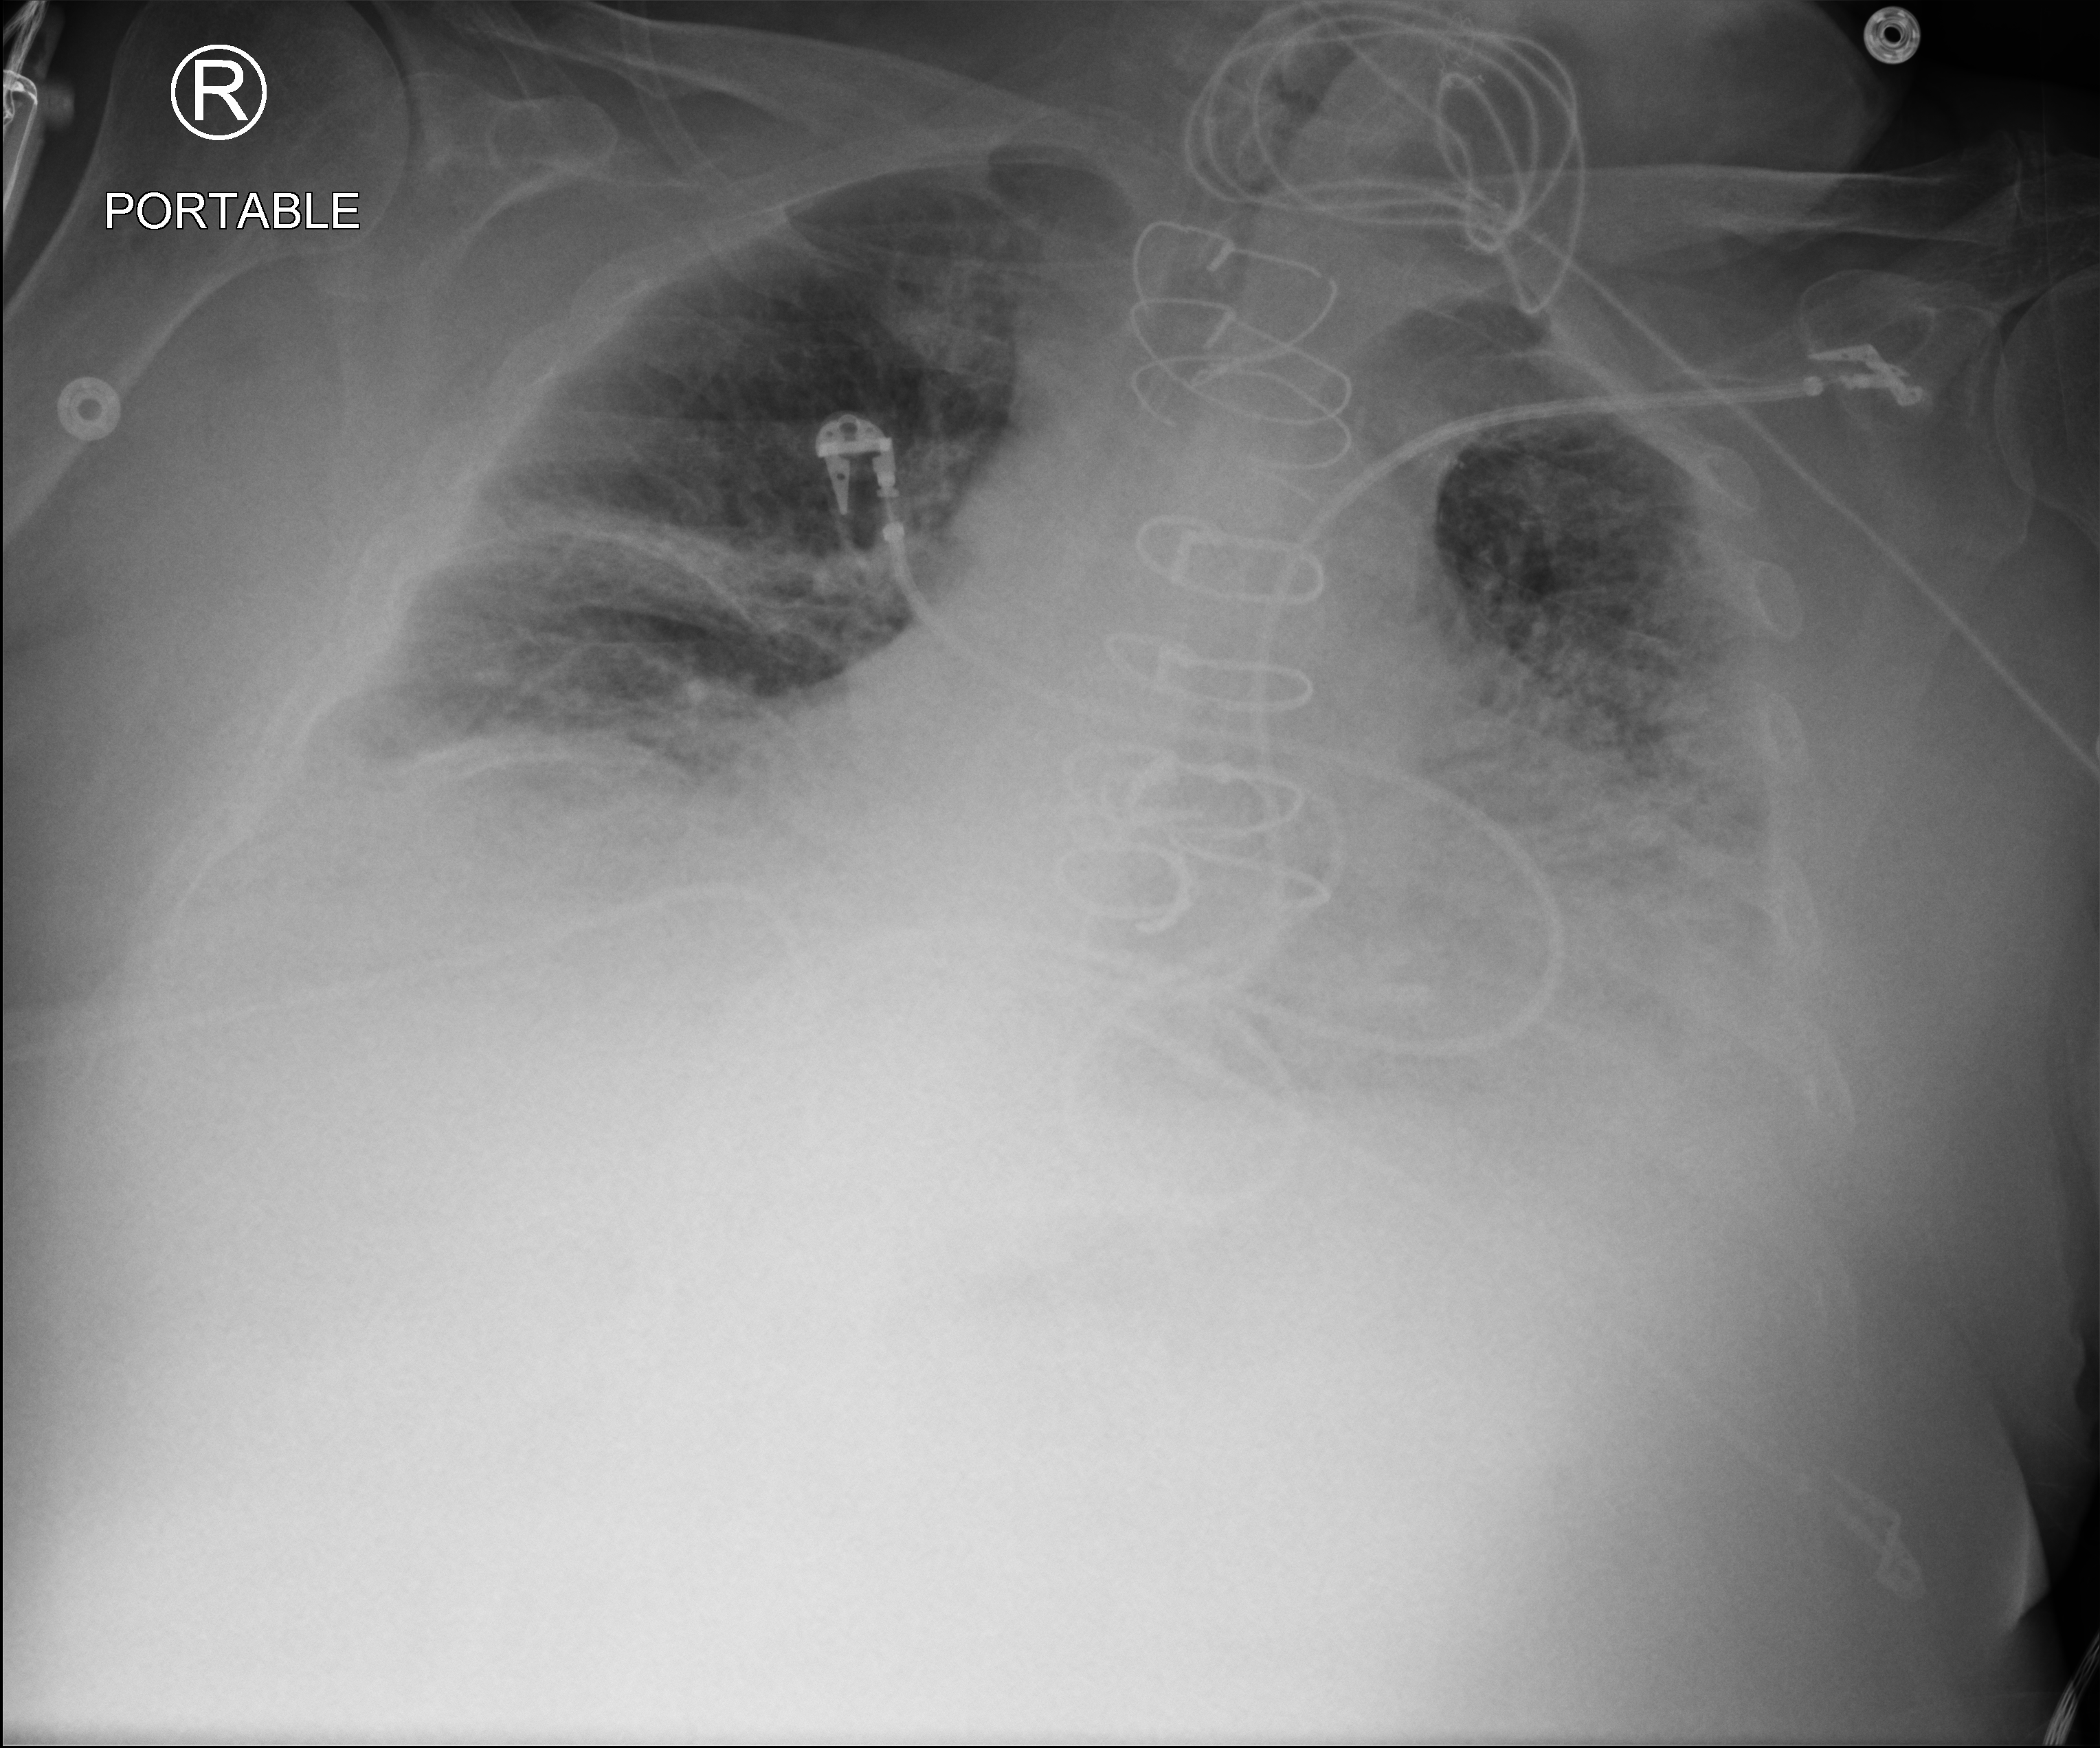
Frontal chest film.
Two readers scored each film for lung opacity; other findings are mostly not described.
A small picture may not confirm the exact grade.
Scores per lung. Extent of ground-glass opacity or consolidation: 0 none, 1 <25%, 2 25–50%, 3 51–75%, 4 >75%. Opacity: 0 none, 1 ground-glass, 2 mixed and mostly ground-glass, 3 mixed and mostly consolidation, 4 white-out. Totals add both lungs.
Reader 1: extent right 2, left 2 (total 4); opacity right 2, left 3 (total 5).
Reader 2: extent right 2, left 3 (total 5); opacity right 3, left 1 (total 4).